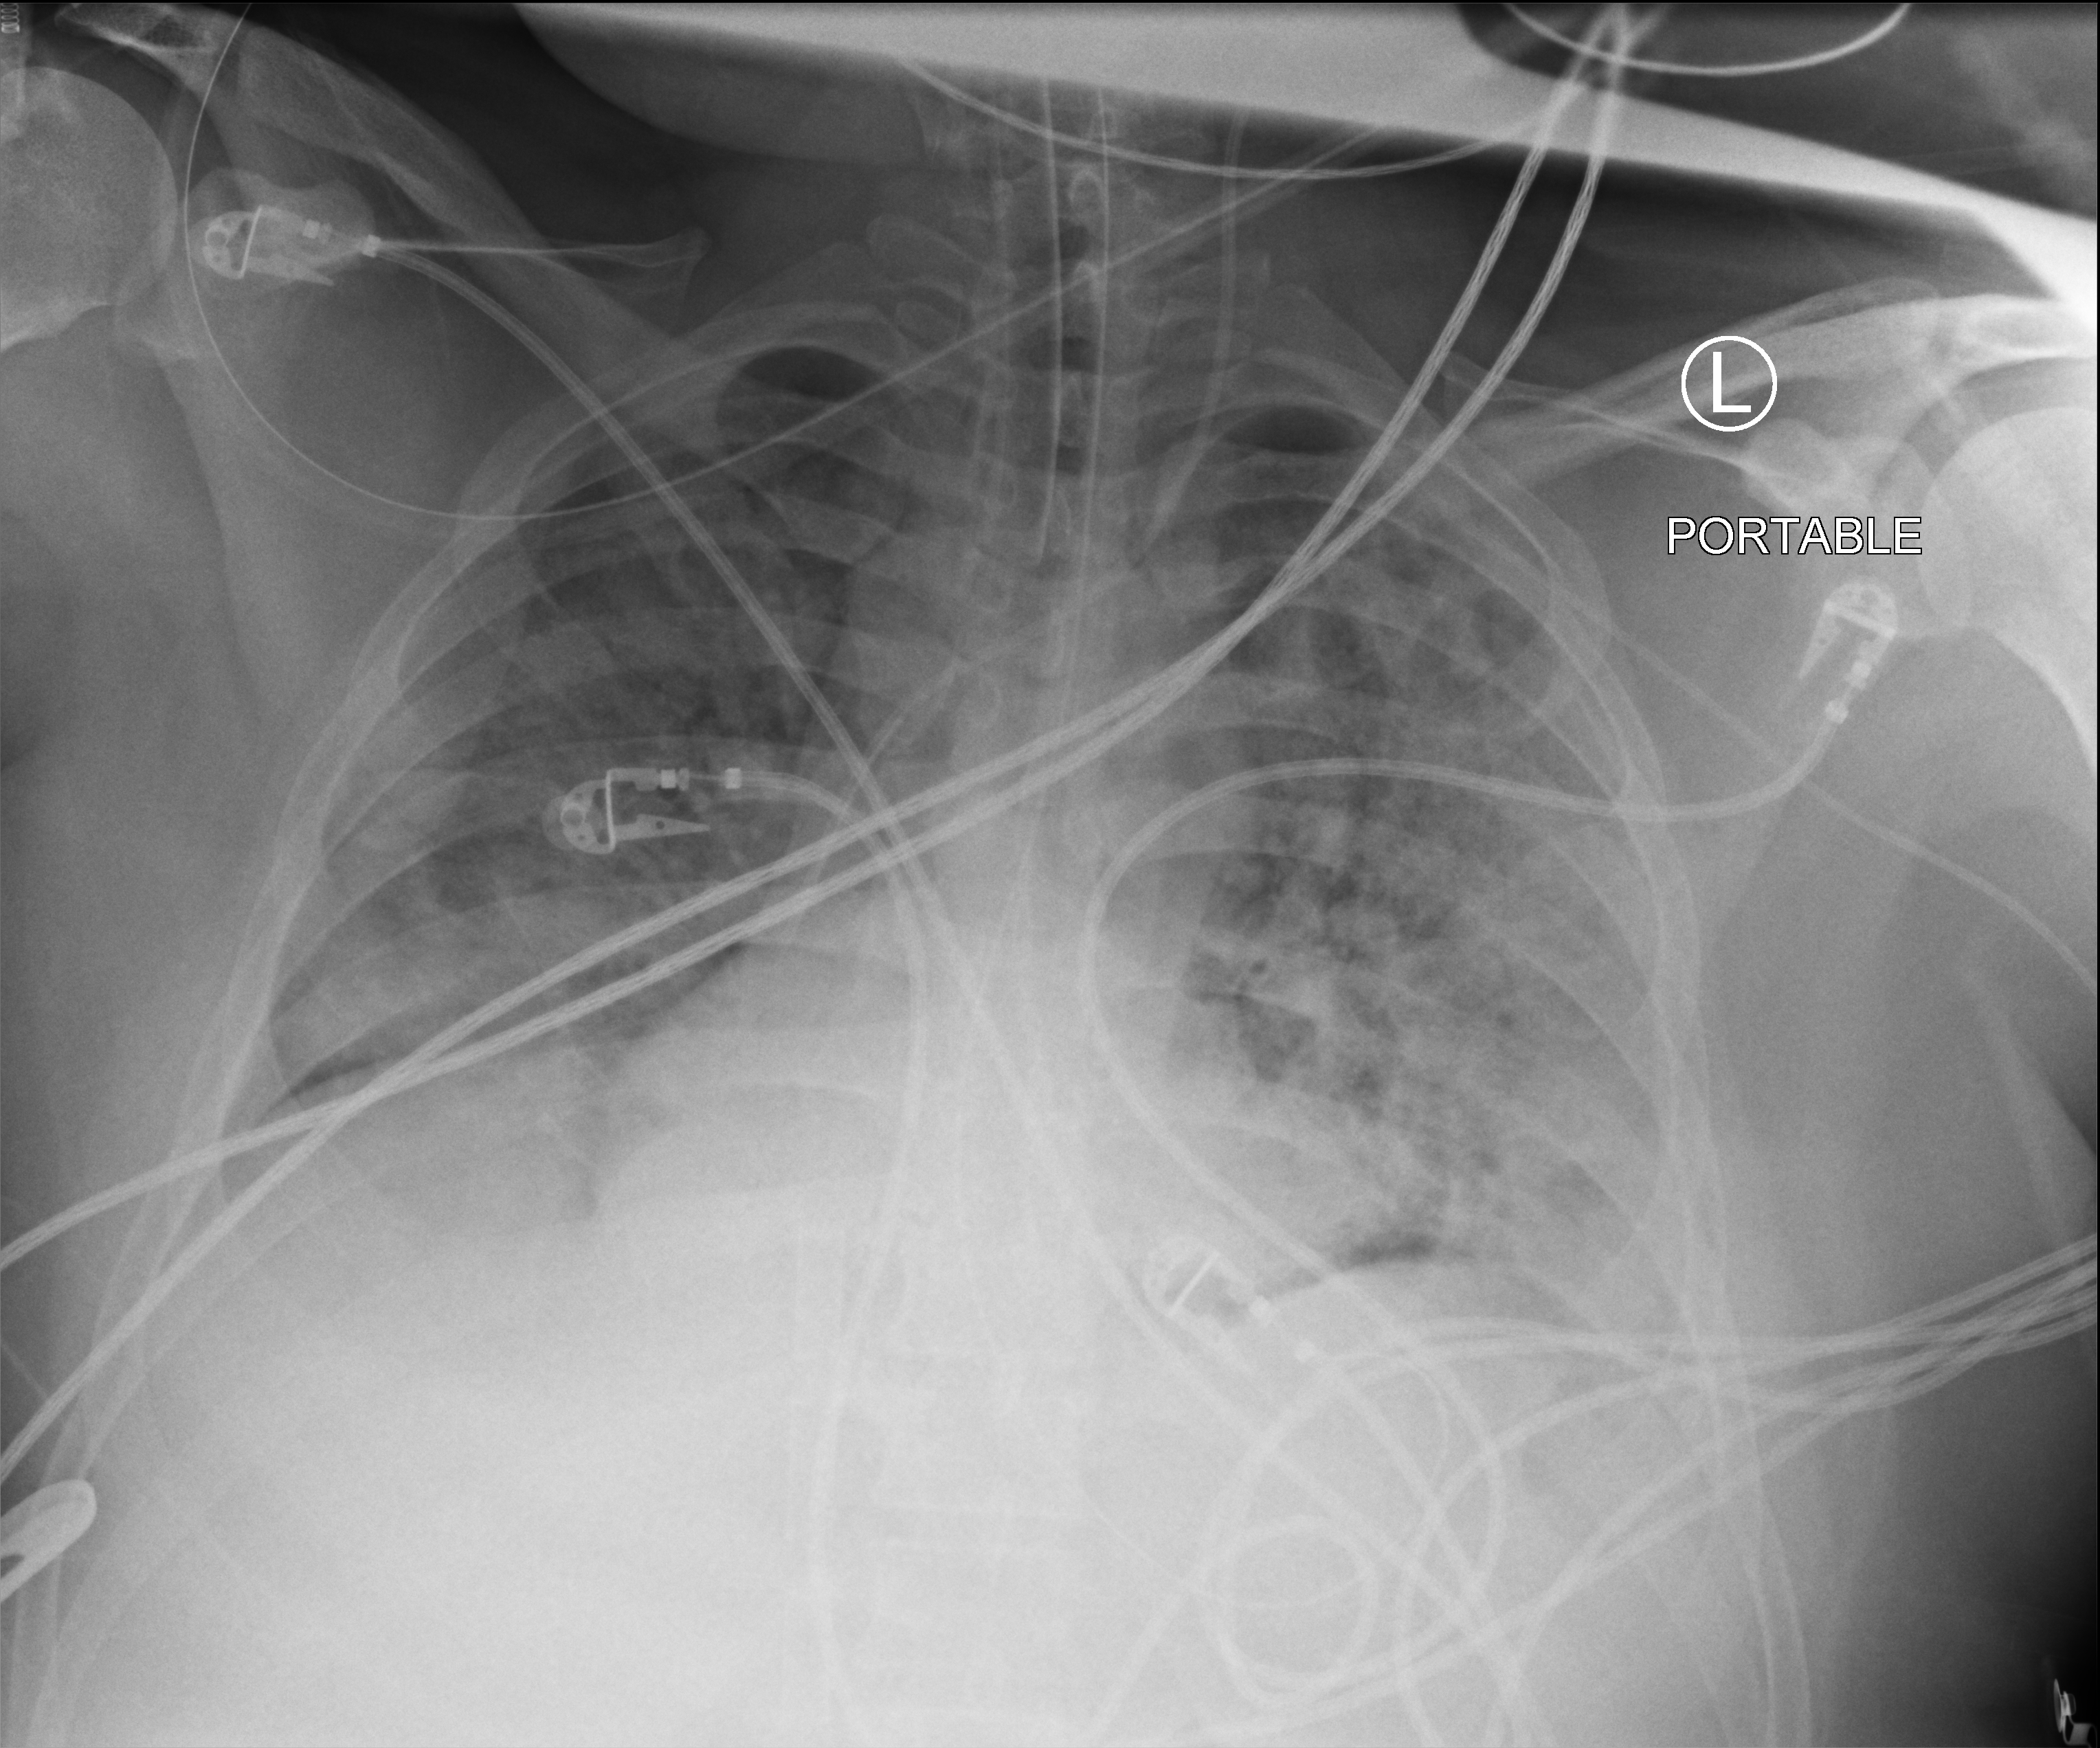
Frontal chest film.
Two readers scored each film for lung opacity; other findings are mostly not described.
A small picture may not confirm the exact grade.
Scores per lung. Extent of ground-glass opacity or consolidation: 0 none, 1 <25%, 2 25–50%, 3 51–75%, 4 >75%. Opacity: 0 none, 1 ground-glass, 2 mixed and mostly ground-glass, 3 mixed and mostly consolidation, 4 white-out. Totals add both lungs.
Reader 1: extent right 4, left 4 (total 8); opacity right 3, left 3 (total 6).
Reader 2: extent right 4, left 4 (total 8); opacity right 3, left 3 (total 6).